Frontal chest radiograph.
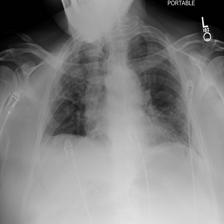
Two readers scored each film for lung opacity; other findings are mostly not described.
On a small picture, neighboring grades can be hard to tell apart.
Right lung: ground-glass opacity, involving up to 50% (readers differ). Left lung: ground-glass opacity, involving under 25%.